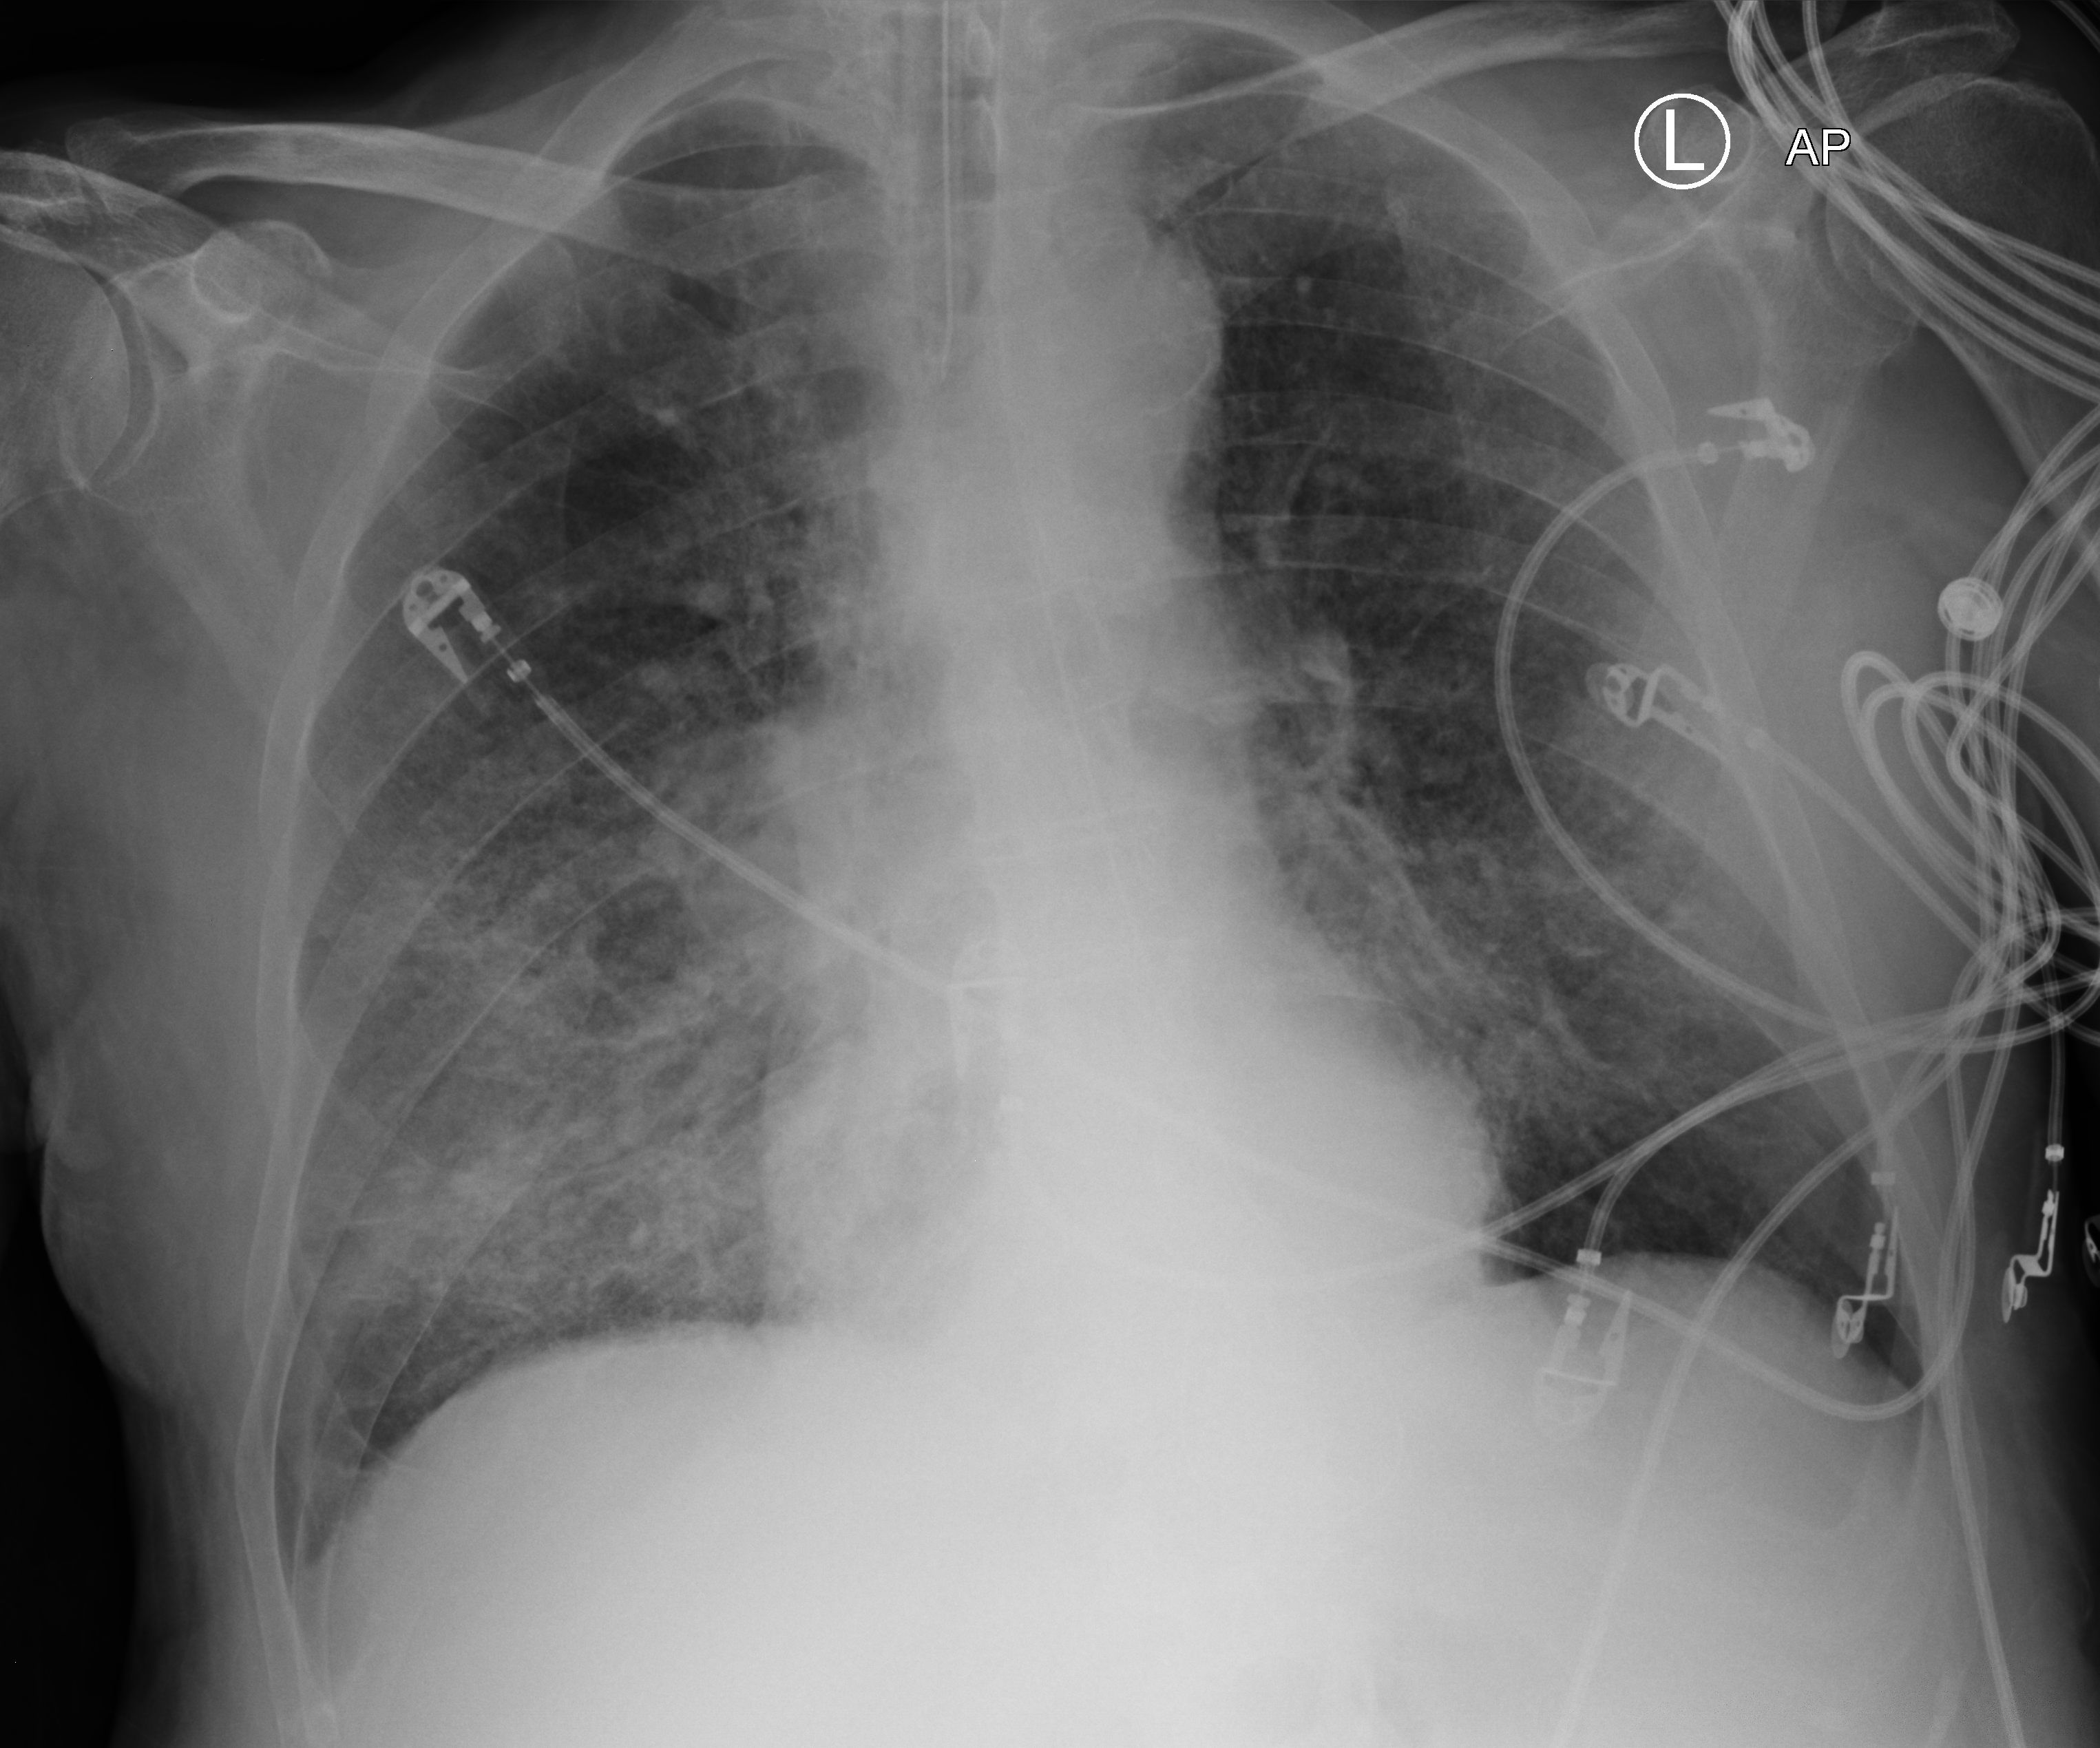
Chest X-ray, frontal view.
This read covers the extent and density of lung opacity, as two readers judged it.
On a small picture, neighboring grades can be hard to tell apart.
Right lung: mixed opacity, mostly ground-glass, involving 51–75%. Left lung: ground-glass opacity, involving 25–75% (readers differ).